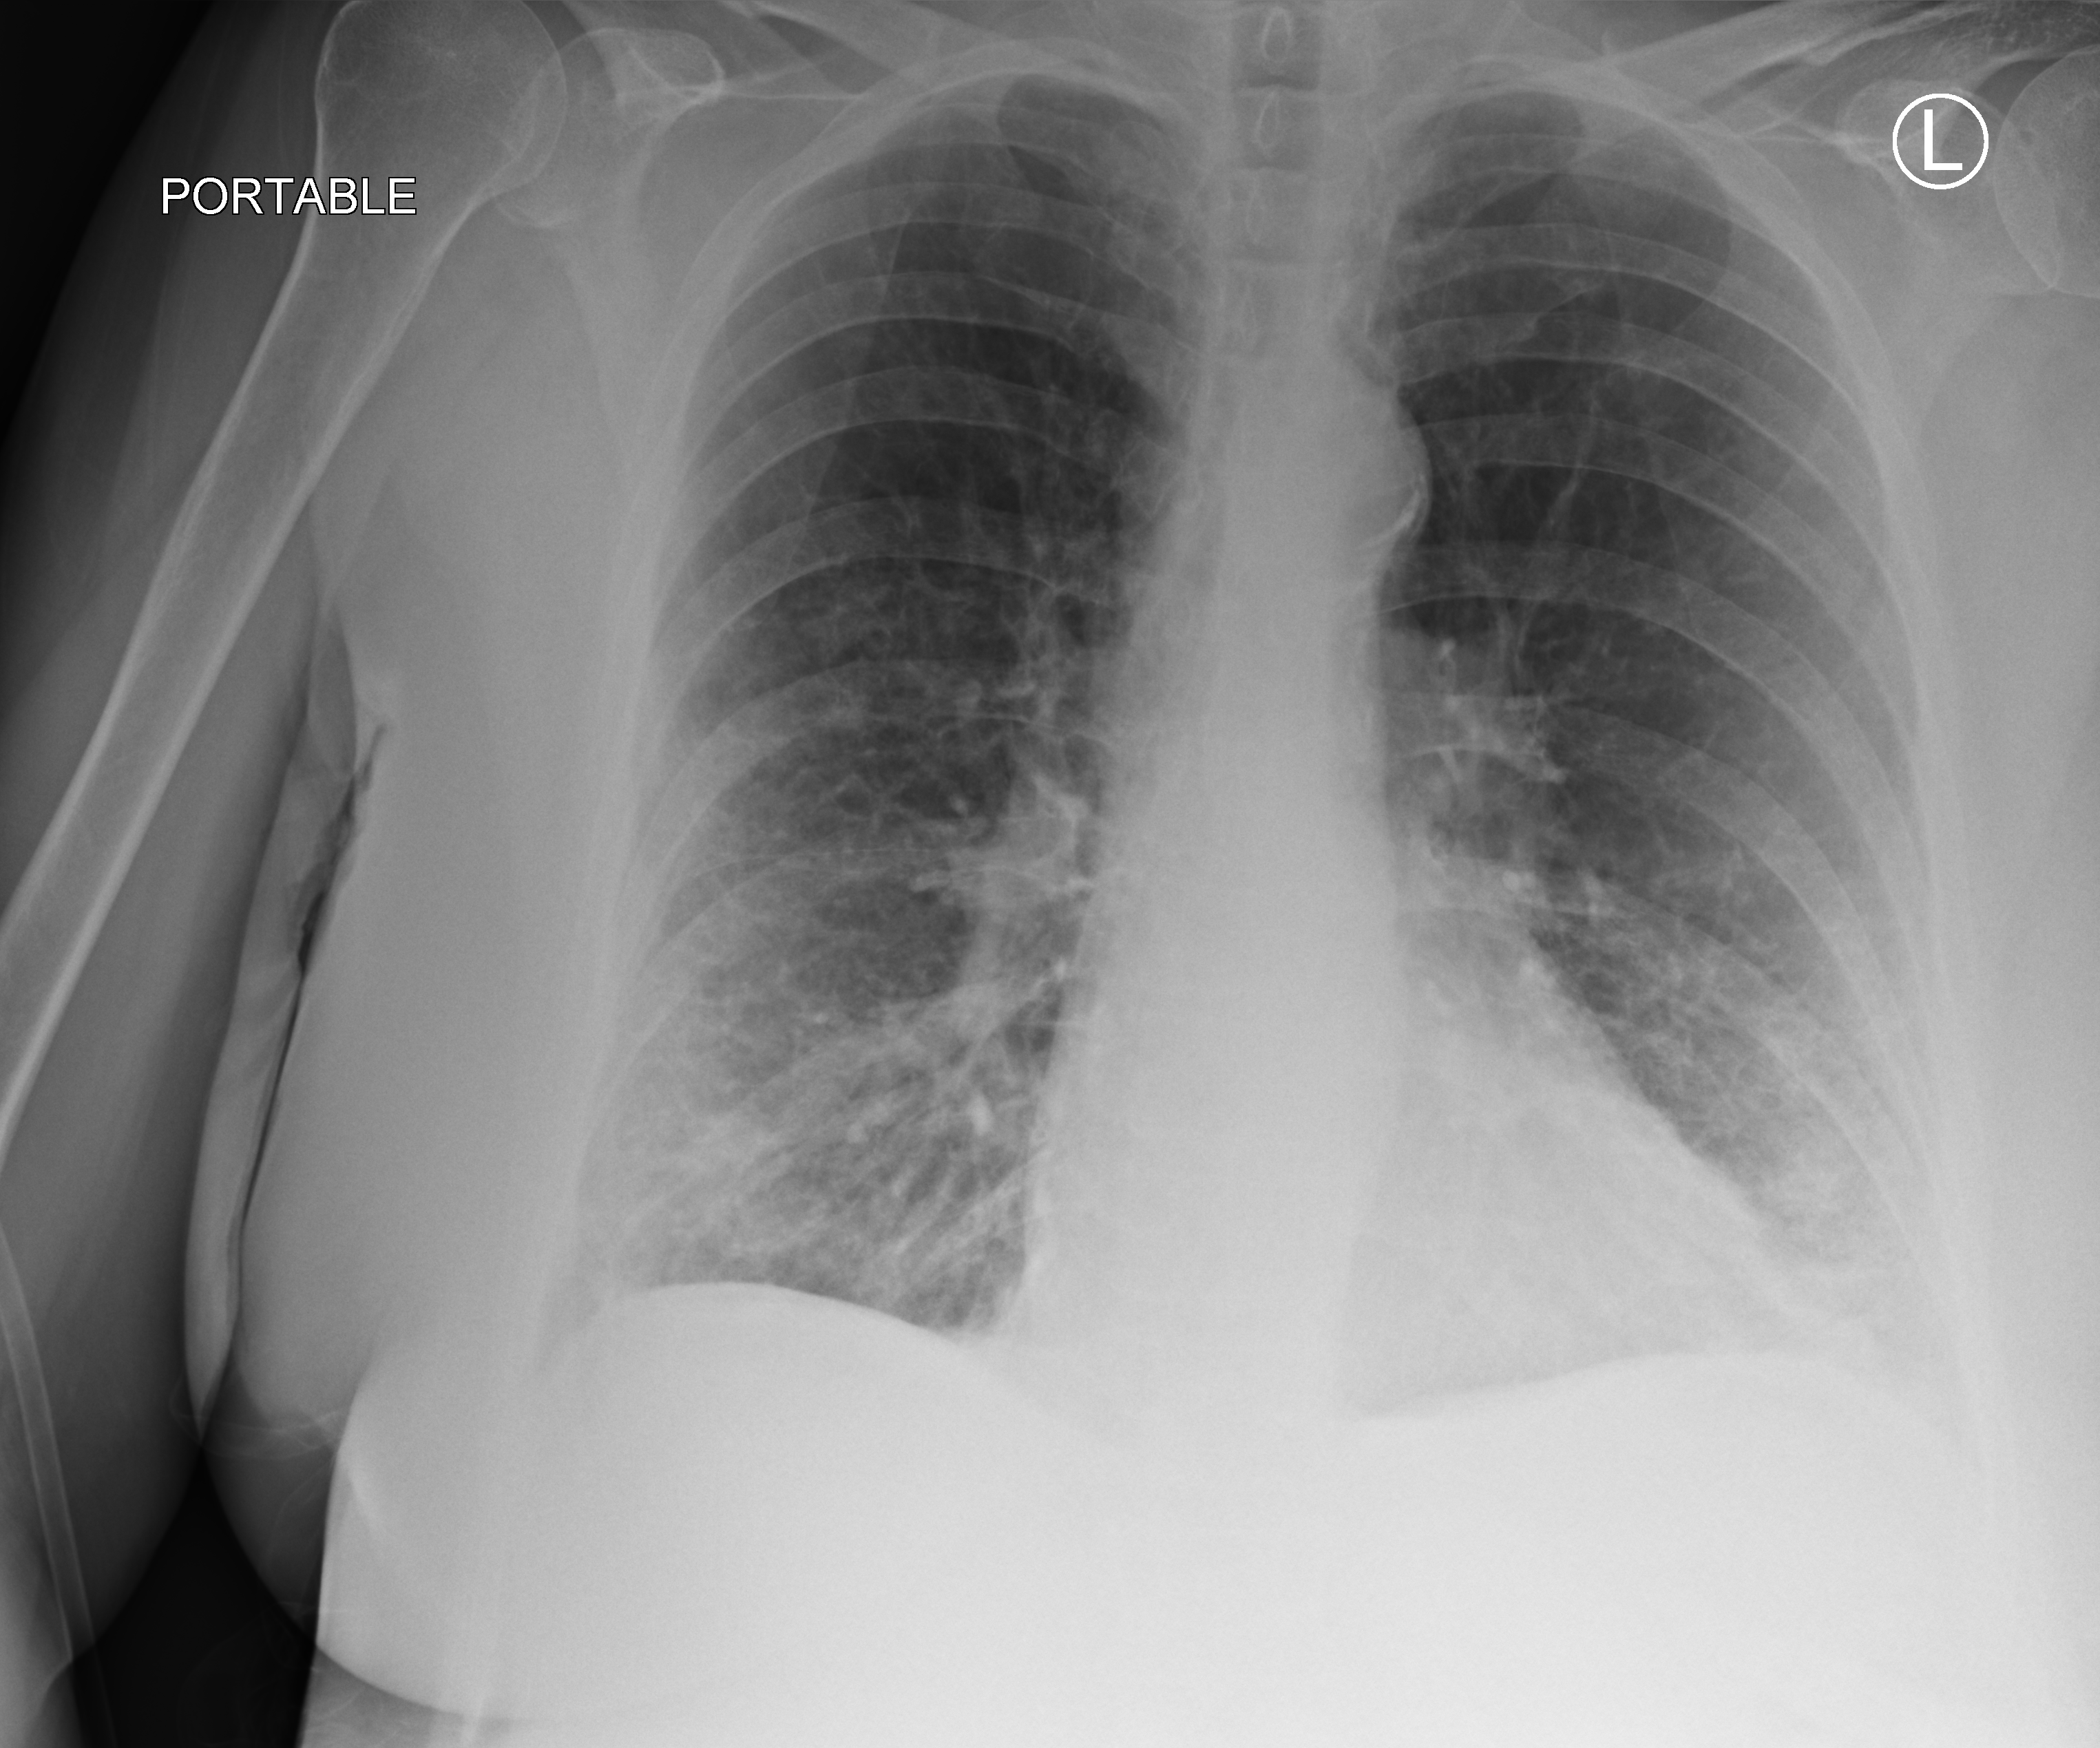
Frontal chest film.
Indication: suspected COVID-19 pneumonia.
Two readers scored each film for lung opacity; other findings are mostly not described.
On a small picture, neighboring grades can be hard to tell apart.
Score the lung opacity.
Right lung: mixed opacity, mostly ground-glass, involving 25–50%. Left lung: mixed opacity, mostly ground-glass, involving 25–50%.